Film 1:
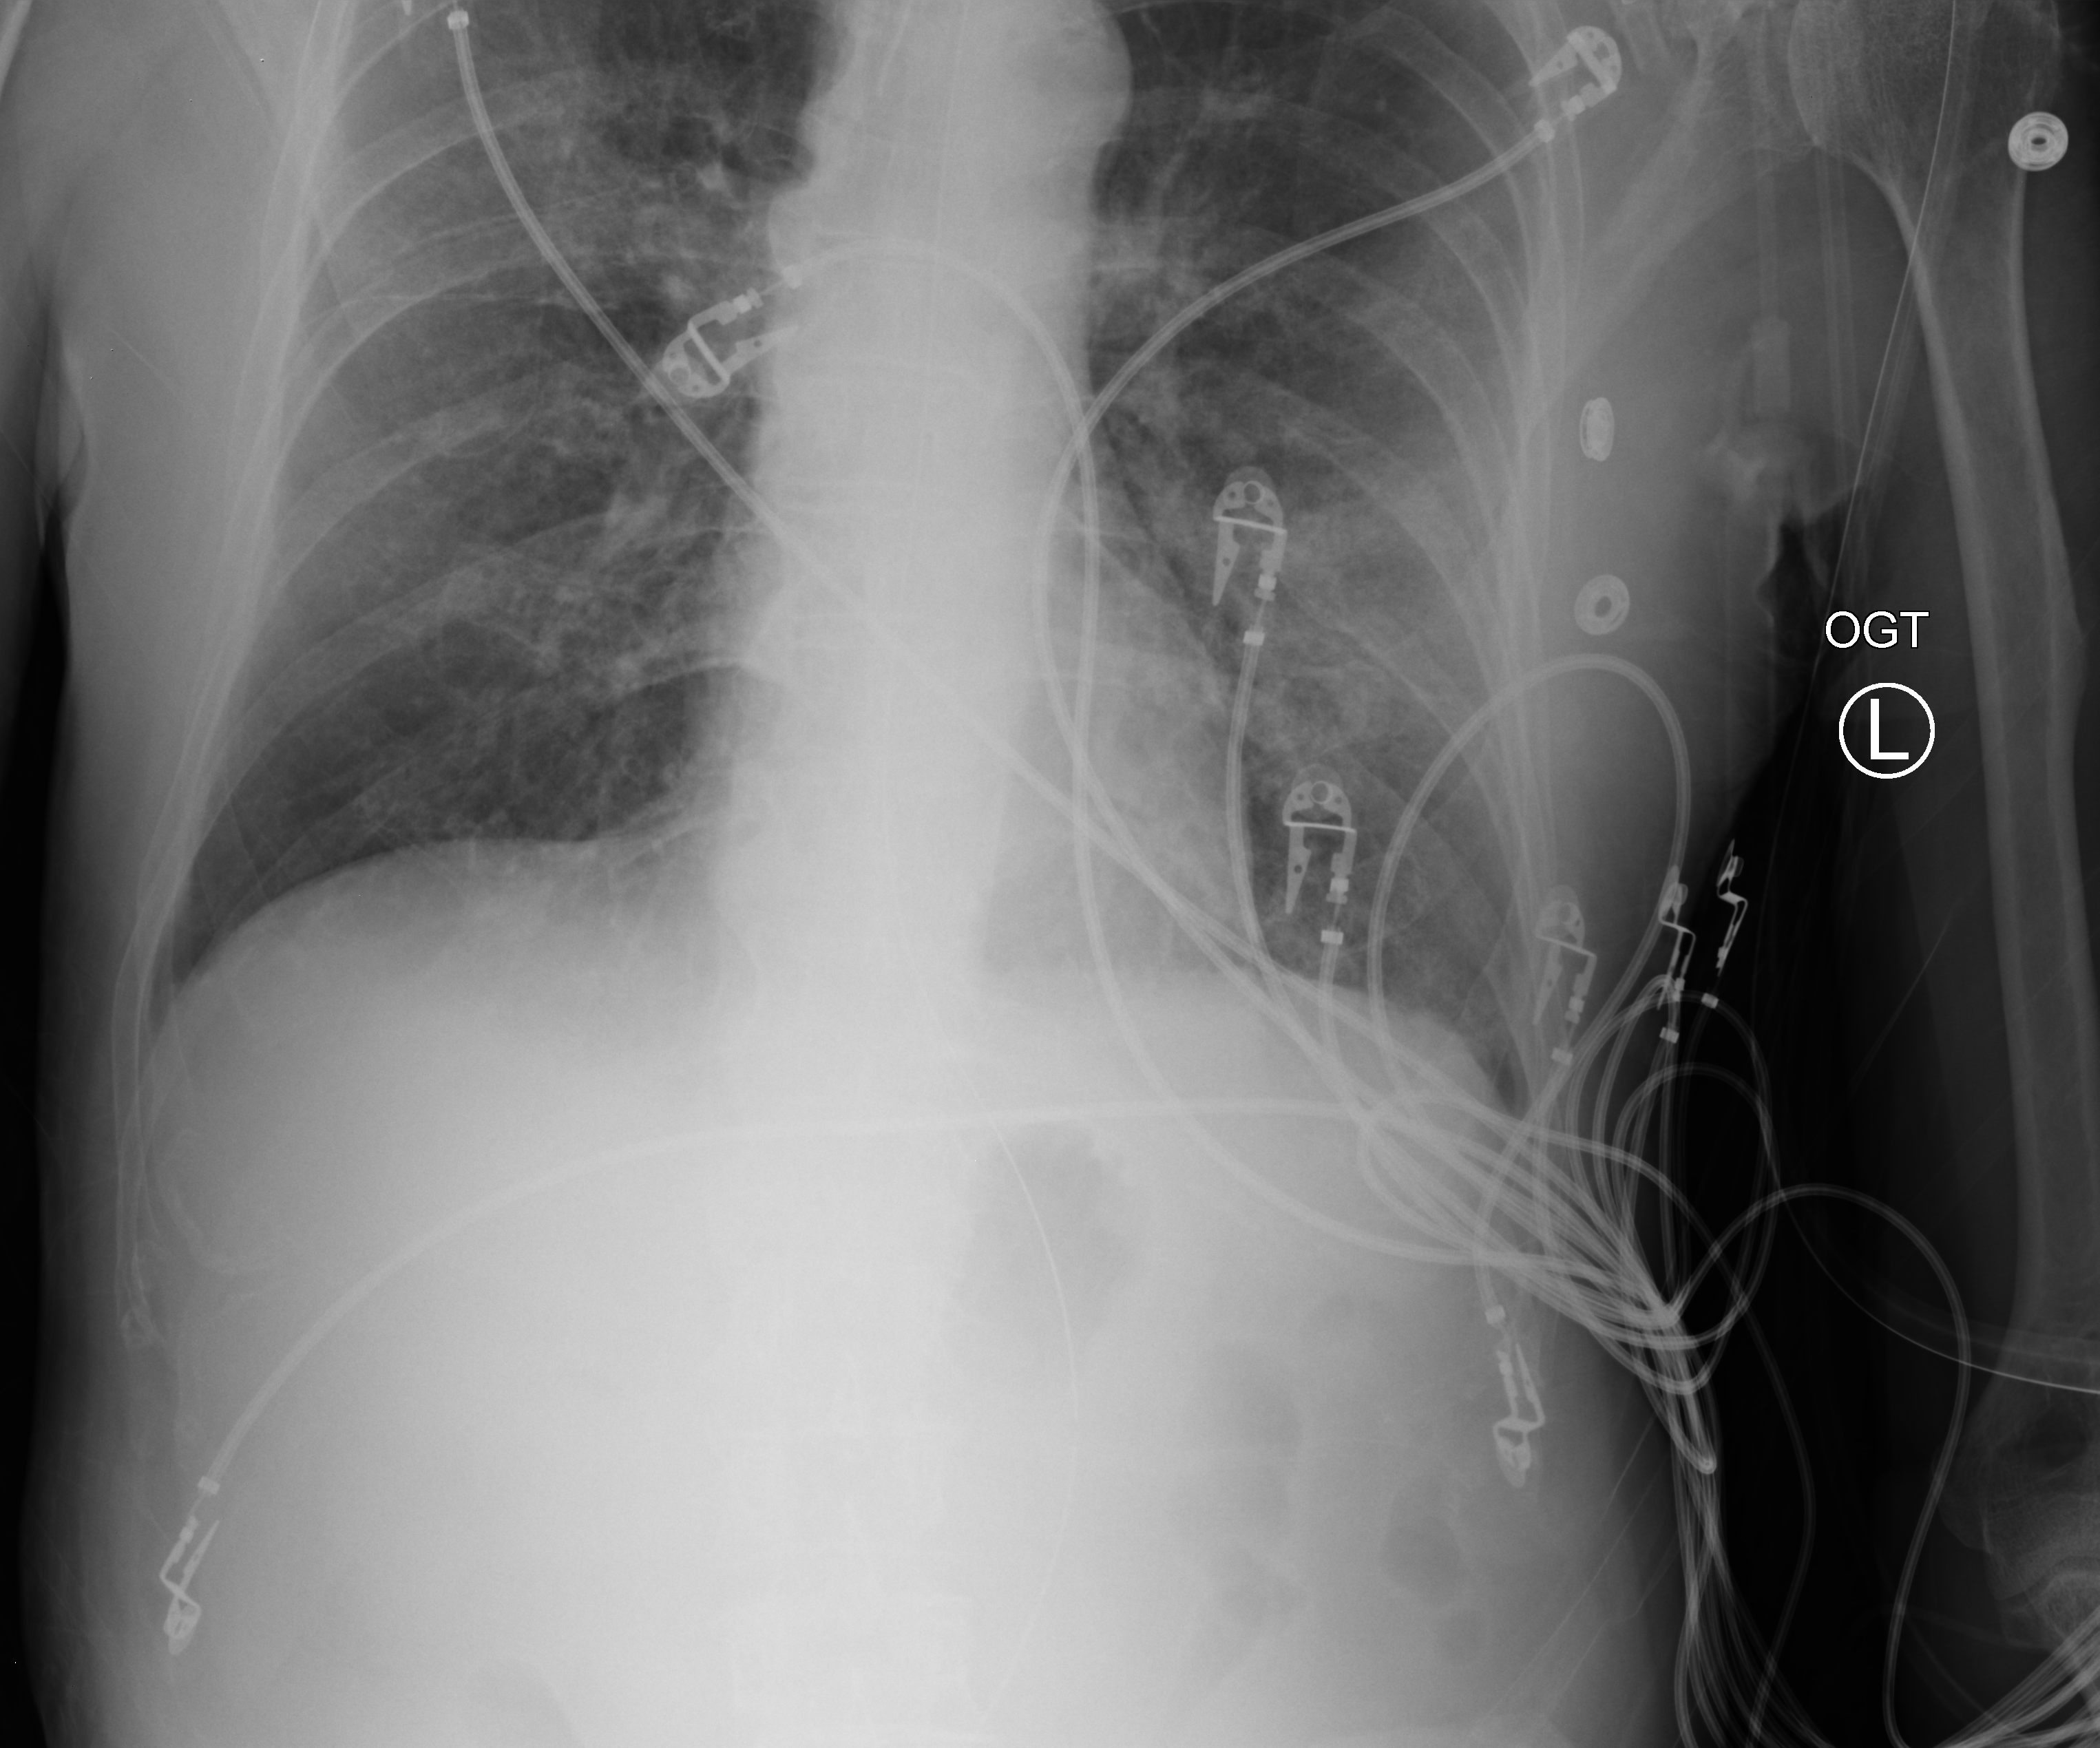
Chest X-ray, frontal view.
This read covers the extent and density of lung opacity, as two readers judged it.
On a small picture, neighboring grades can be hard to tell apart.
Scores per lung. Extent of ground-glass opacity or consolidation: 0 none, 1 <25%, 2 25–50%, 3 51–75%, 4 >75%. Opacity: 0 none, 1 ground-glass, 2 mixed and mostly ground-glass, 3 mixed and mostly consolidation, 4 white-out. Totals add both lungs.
Reader 1: extent right 3, left 2 (total 5); opacity right 1, left 2 (total 3).
Reader 2: extent right 3, left 3 (total 6); opacity right 2, left 2 (total 4).
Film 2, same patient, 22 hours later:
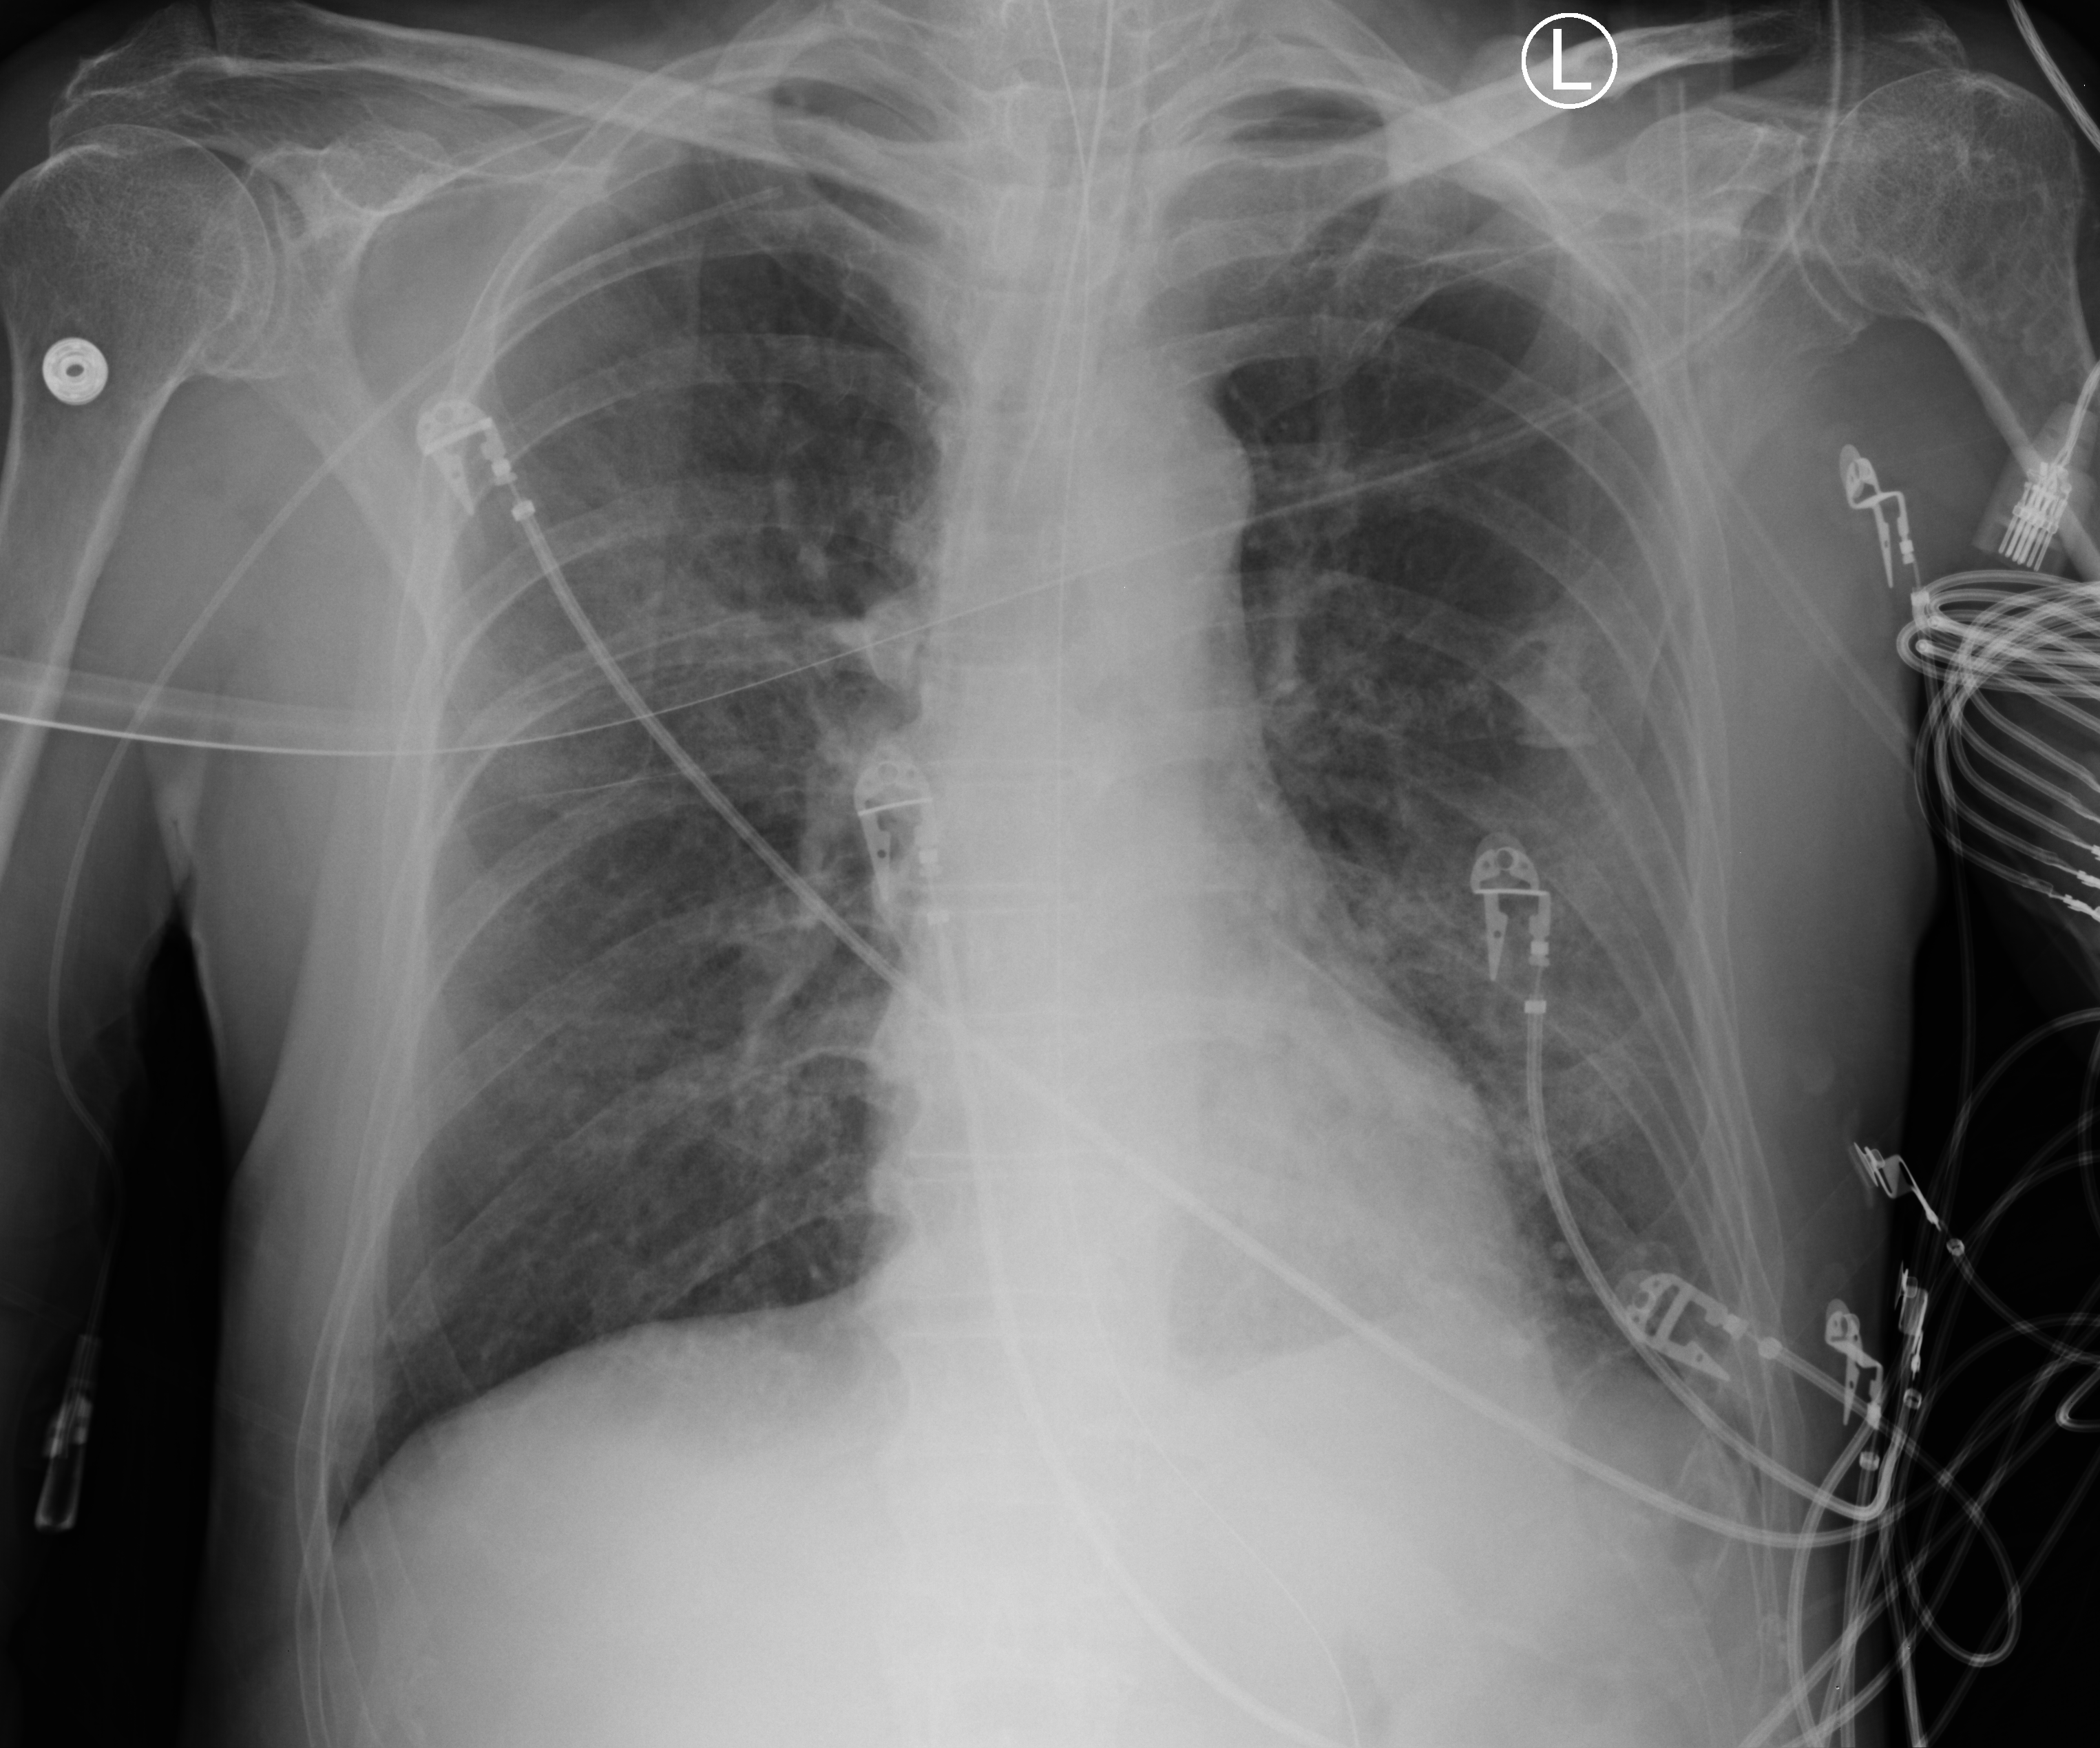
Reader 1: extent right 3, left 2 (total 5); opacity right 1, left 2 (total 3).
Reader 2: extent right 3, left 3 (total 6); opacity right 1, left 1 (total 2).
Mean total extent is 5.5 of 8 on both the first and the last film.